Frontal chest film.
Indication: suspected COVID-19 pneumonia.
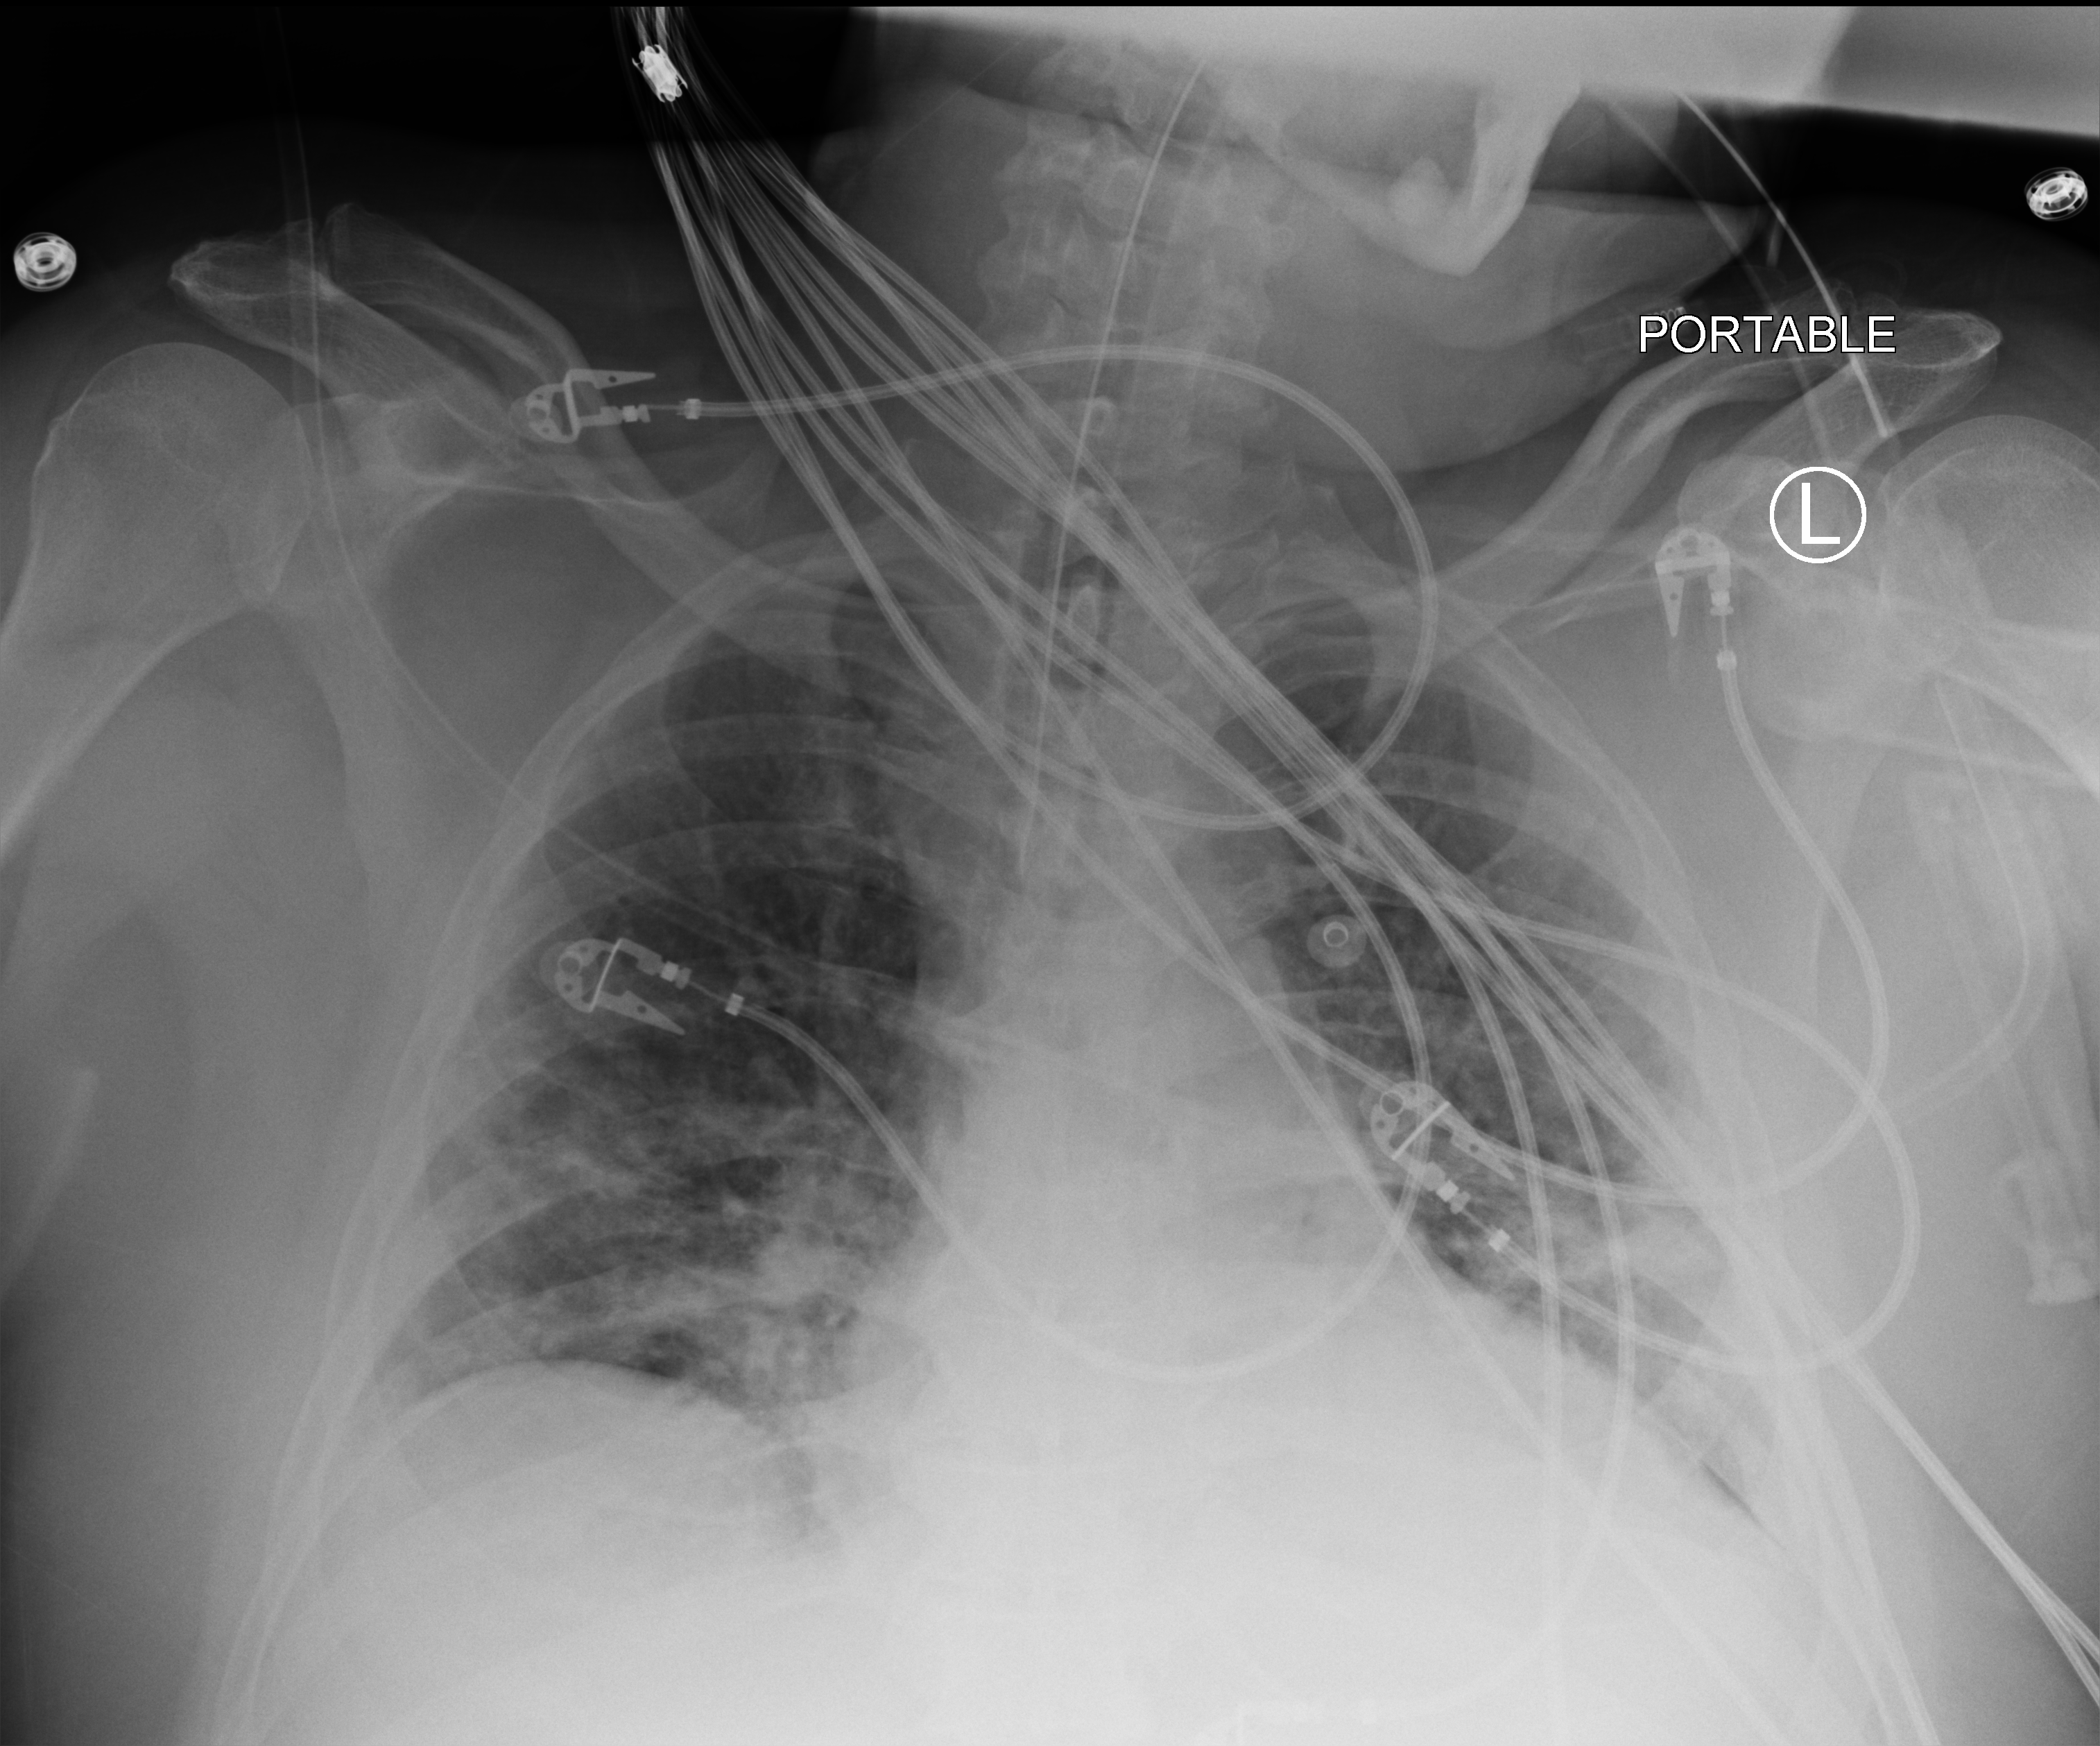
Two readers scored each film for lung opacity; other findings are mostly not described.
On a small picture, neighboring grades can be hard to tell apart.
Right lung: one reader saw mixed opacity, mostly consolidation, involving 25–50%; the other saw mixed opacity, mostly ground-glass, involving 25–50%. Left lung: one reader saw mixed opacity, mostly consolidation, involving 25–50%; the other saw mixed opacity, mostly ground-glass, involving 25–50%.